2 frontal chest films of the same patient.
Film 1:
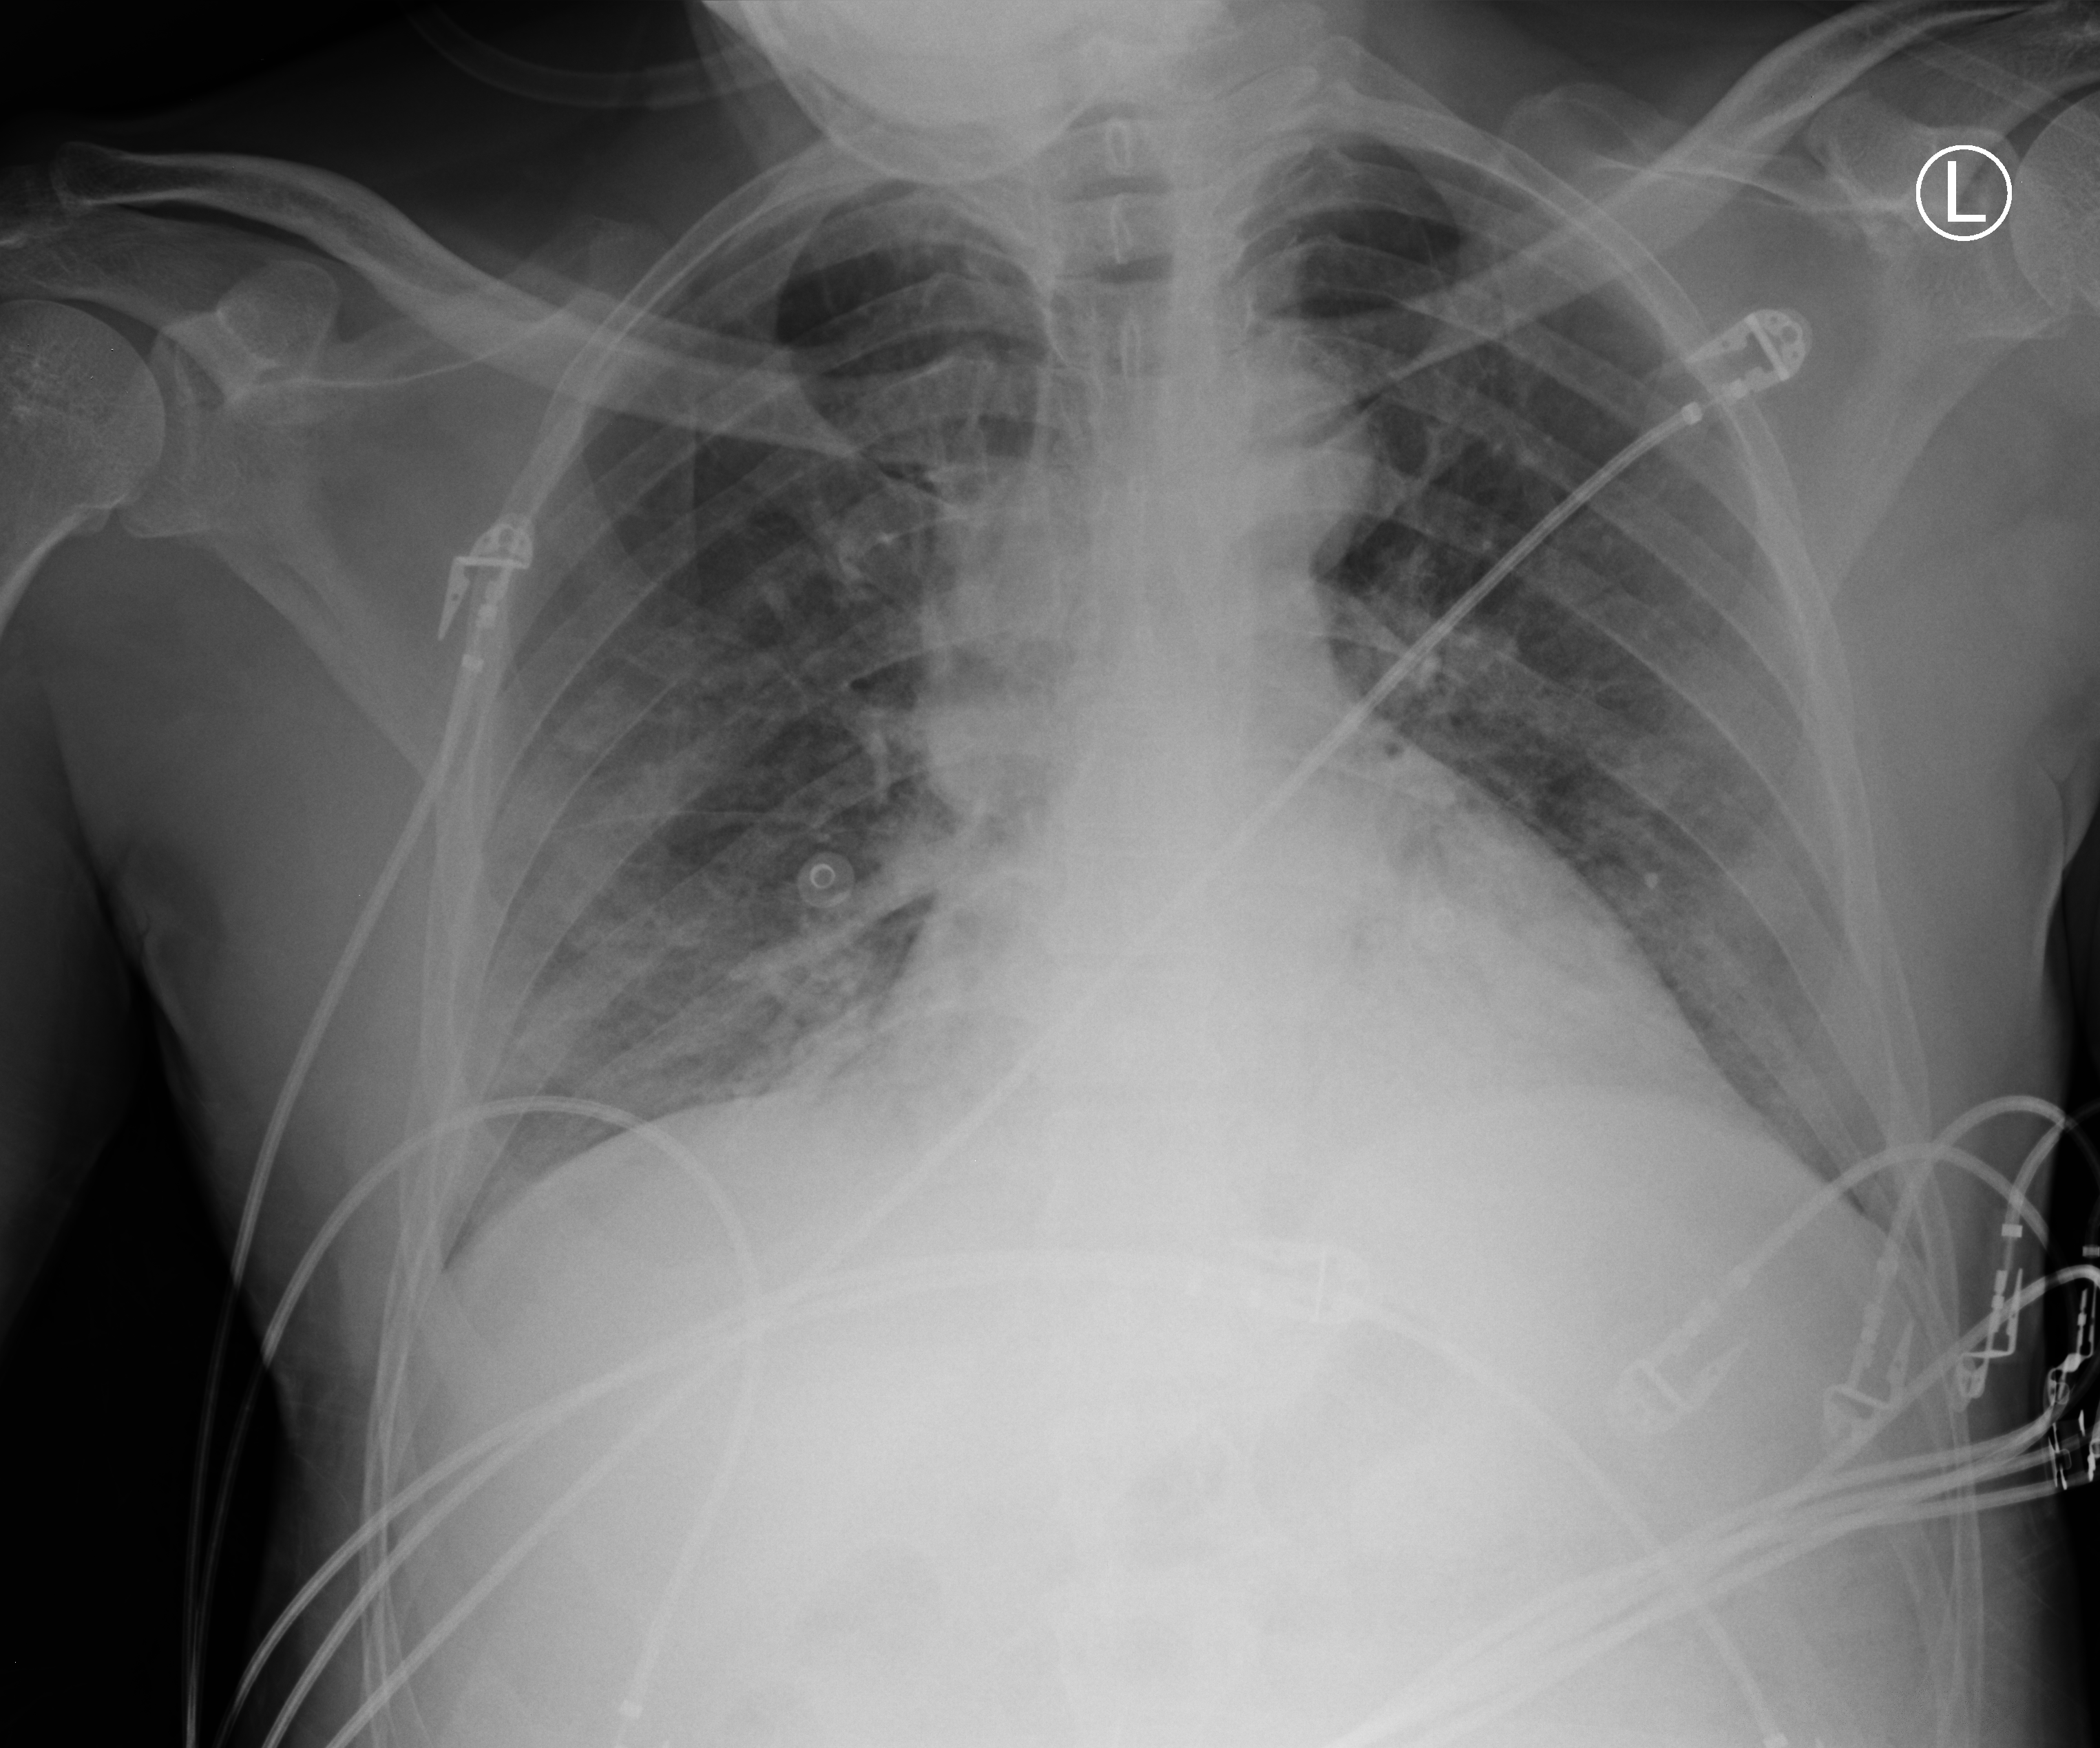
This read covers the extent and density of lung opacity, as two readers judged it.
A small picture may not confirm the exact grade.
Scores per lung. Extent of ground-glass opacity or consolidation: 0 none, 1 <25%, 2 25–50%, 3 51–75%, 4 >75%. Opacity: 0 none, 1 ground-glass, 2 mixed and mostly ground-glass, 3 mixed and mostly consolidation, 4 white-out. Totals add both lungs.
Reader 1: extent right 2, left 2 (total 4); opacity right 1, left 1 (total 2).
Reader 2: extent right 2, left 2 (total 4); opacity right 2, left 2 (total 4).
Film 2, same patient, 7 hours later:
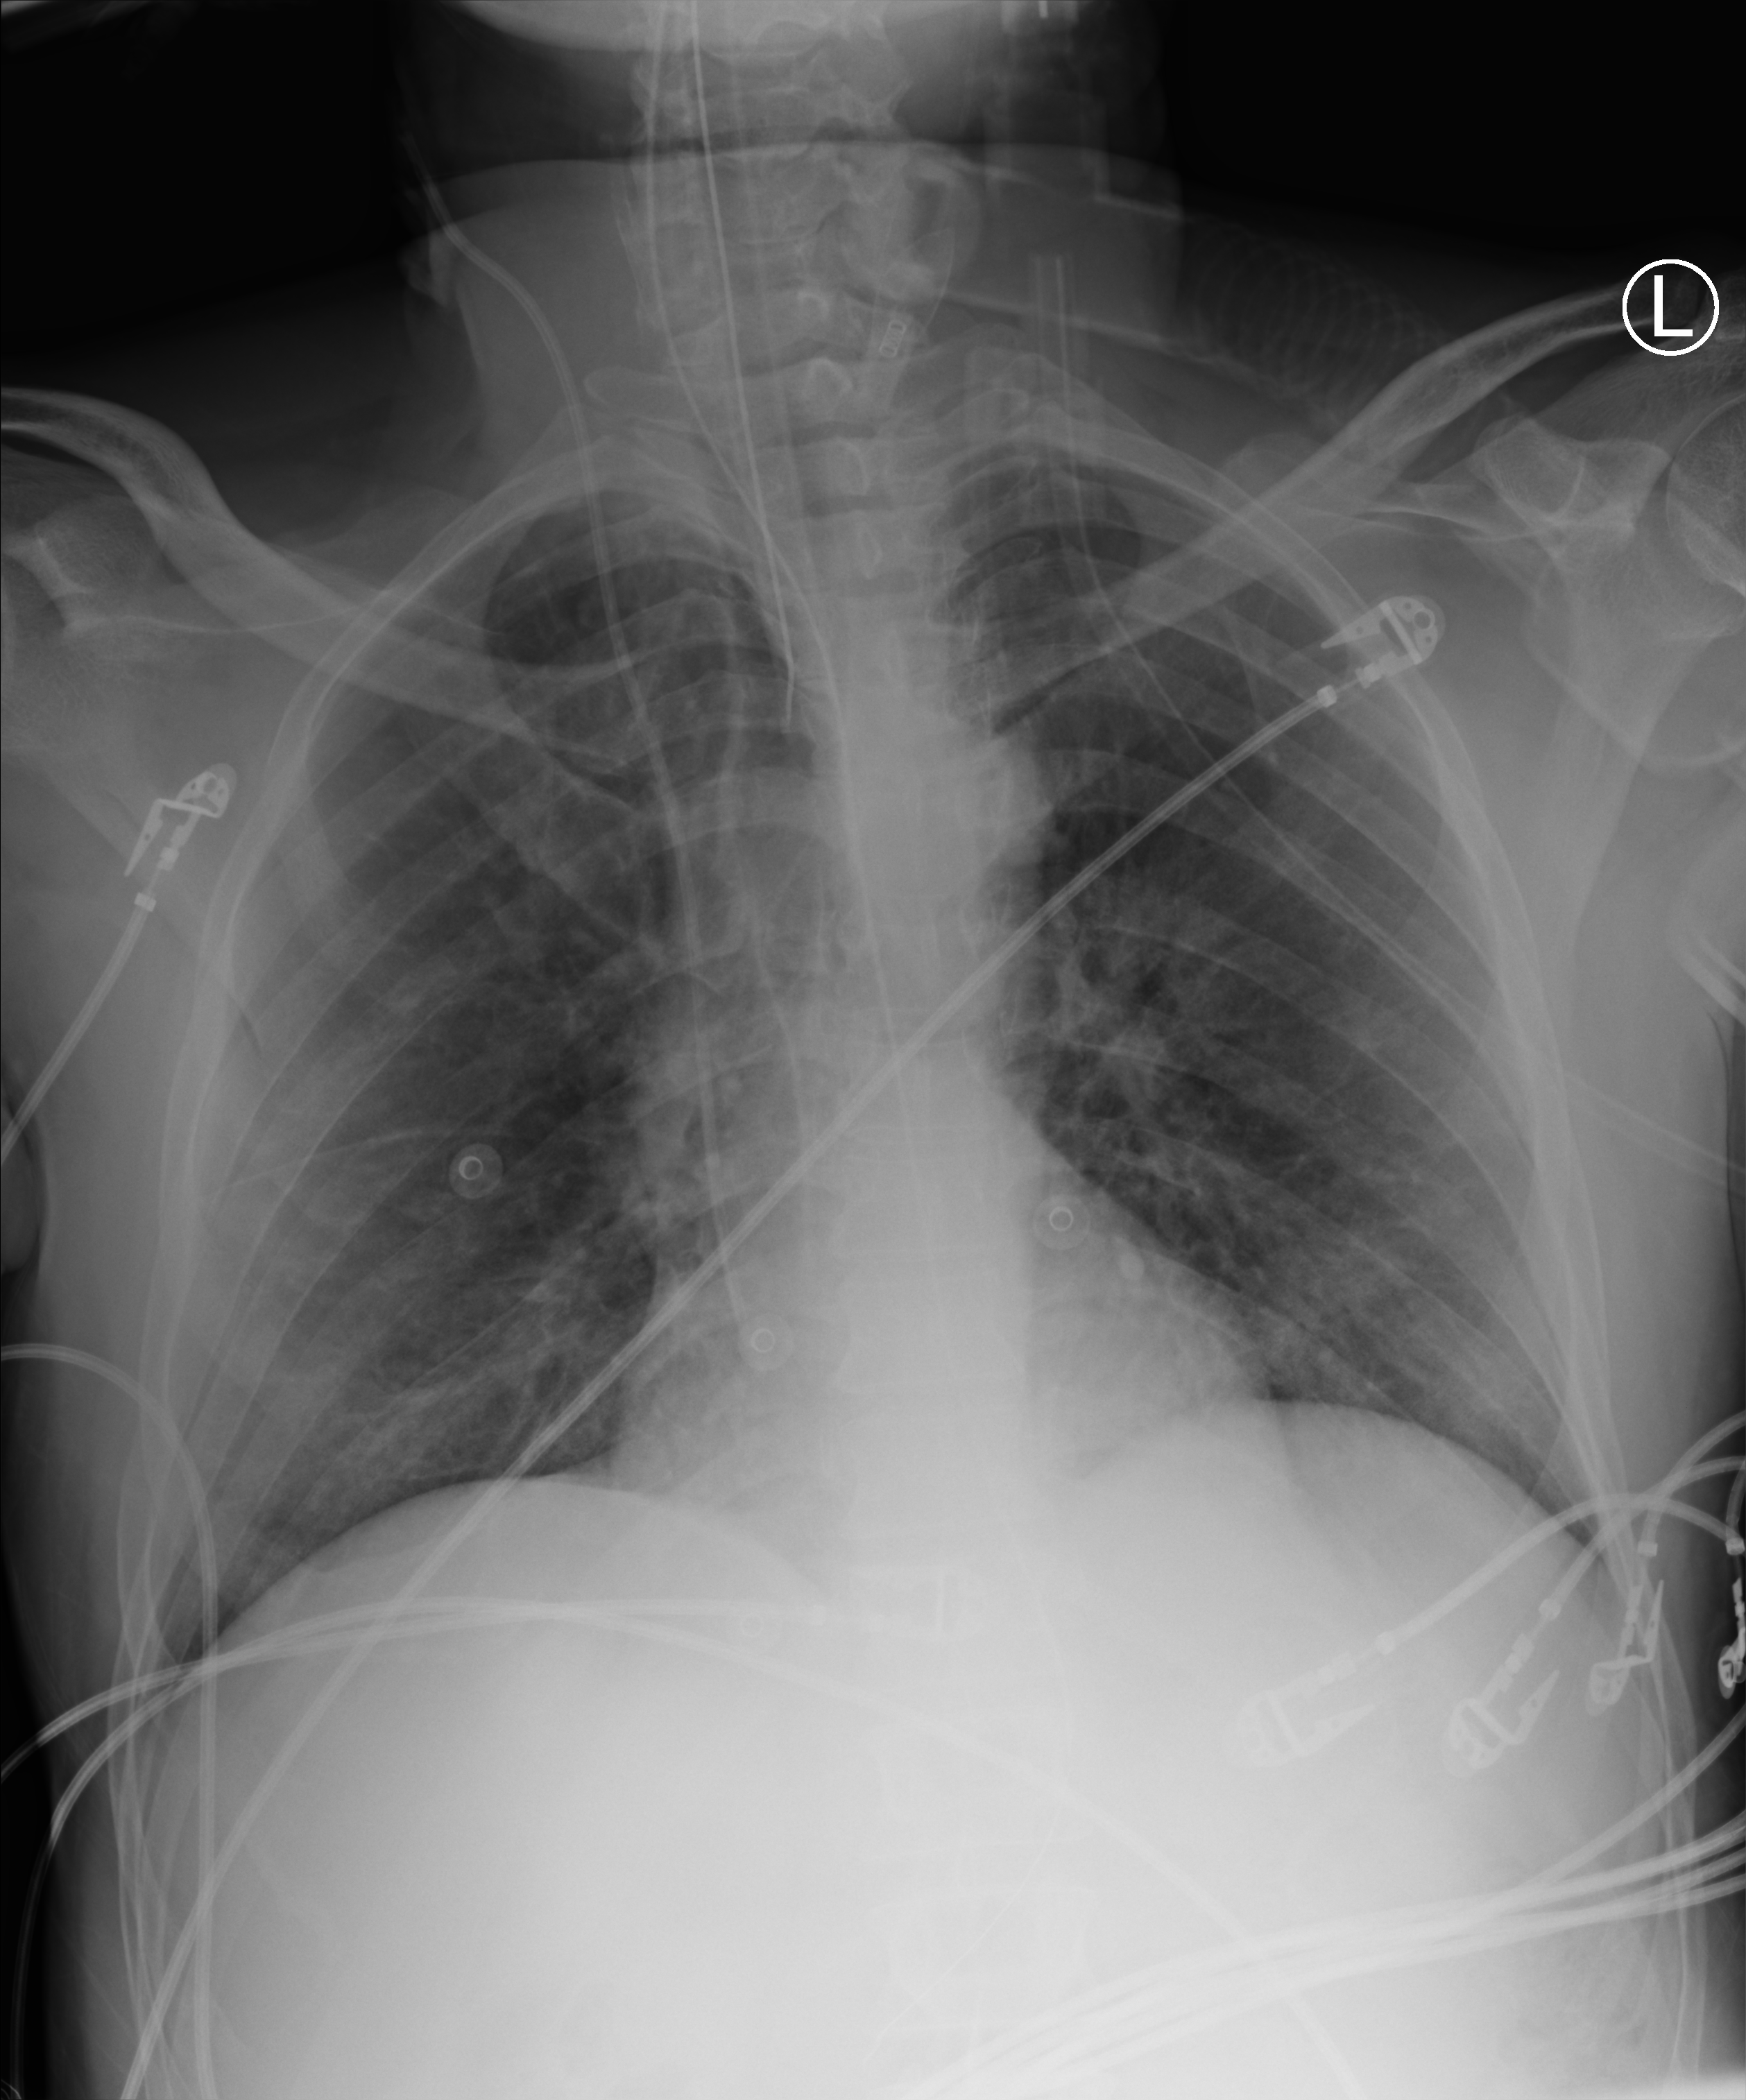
Reader 1: extent right 1, left 1 (total 2); opacity right 1, left 1 (total 2).
Reader 2: extent right 2, left 2 (total 4); opacity right 2, left 2 (total 4).
From the first film to the last, mean total extent fell from 4 to 3 of 8.